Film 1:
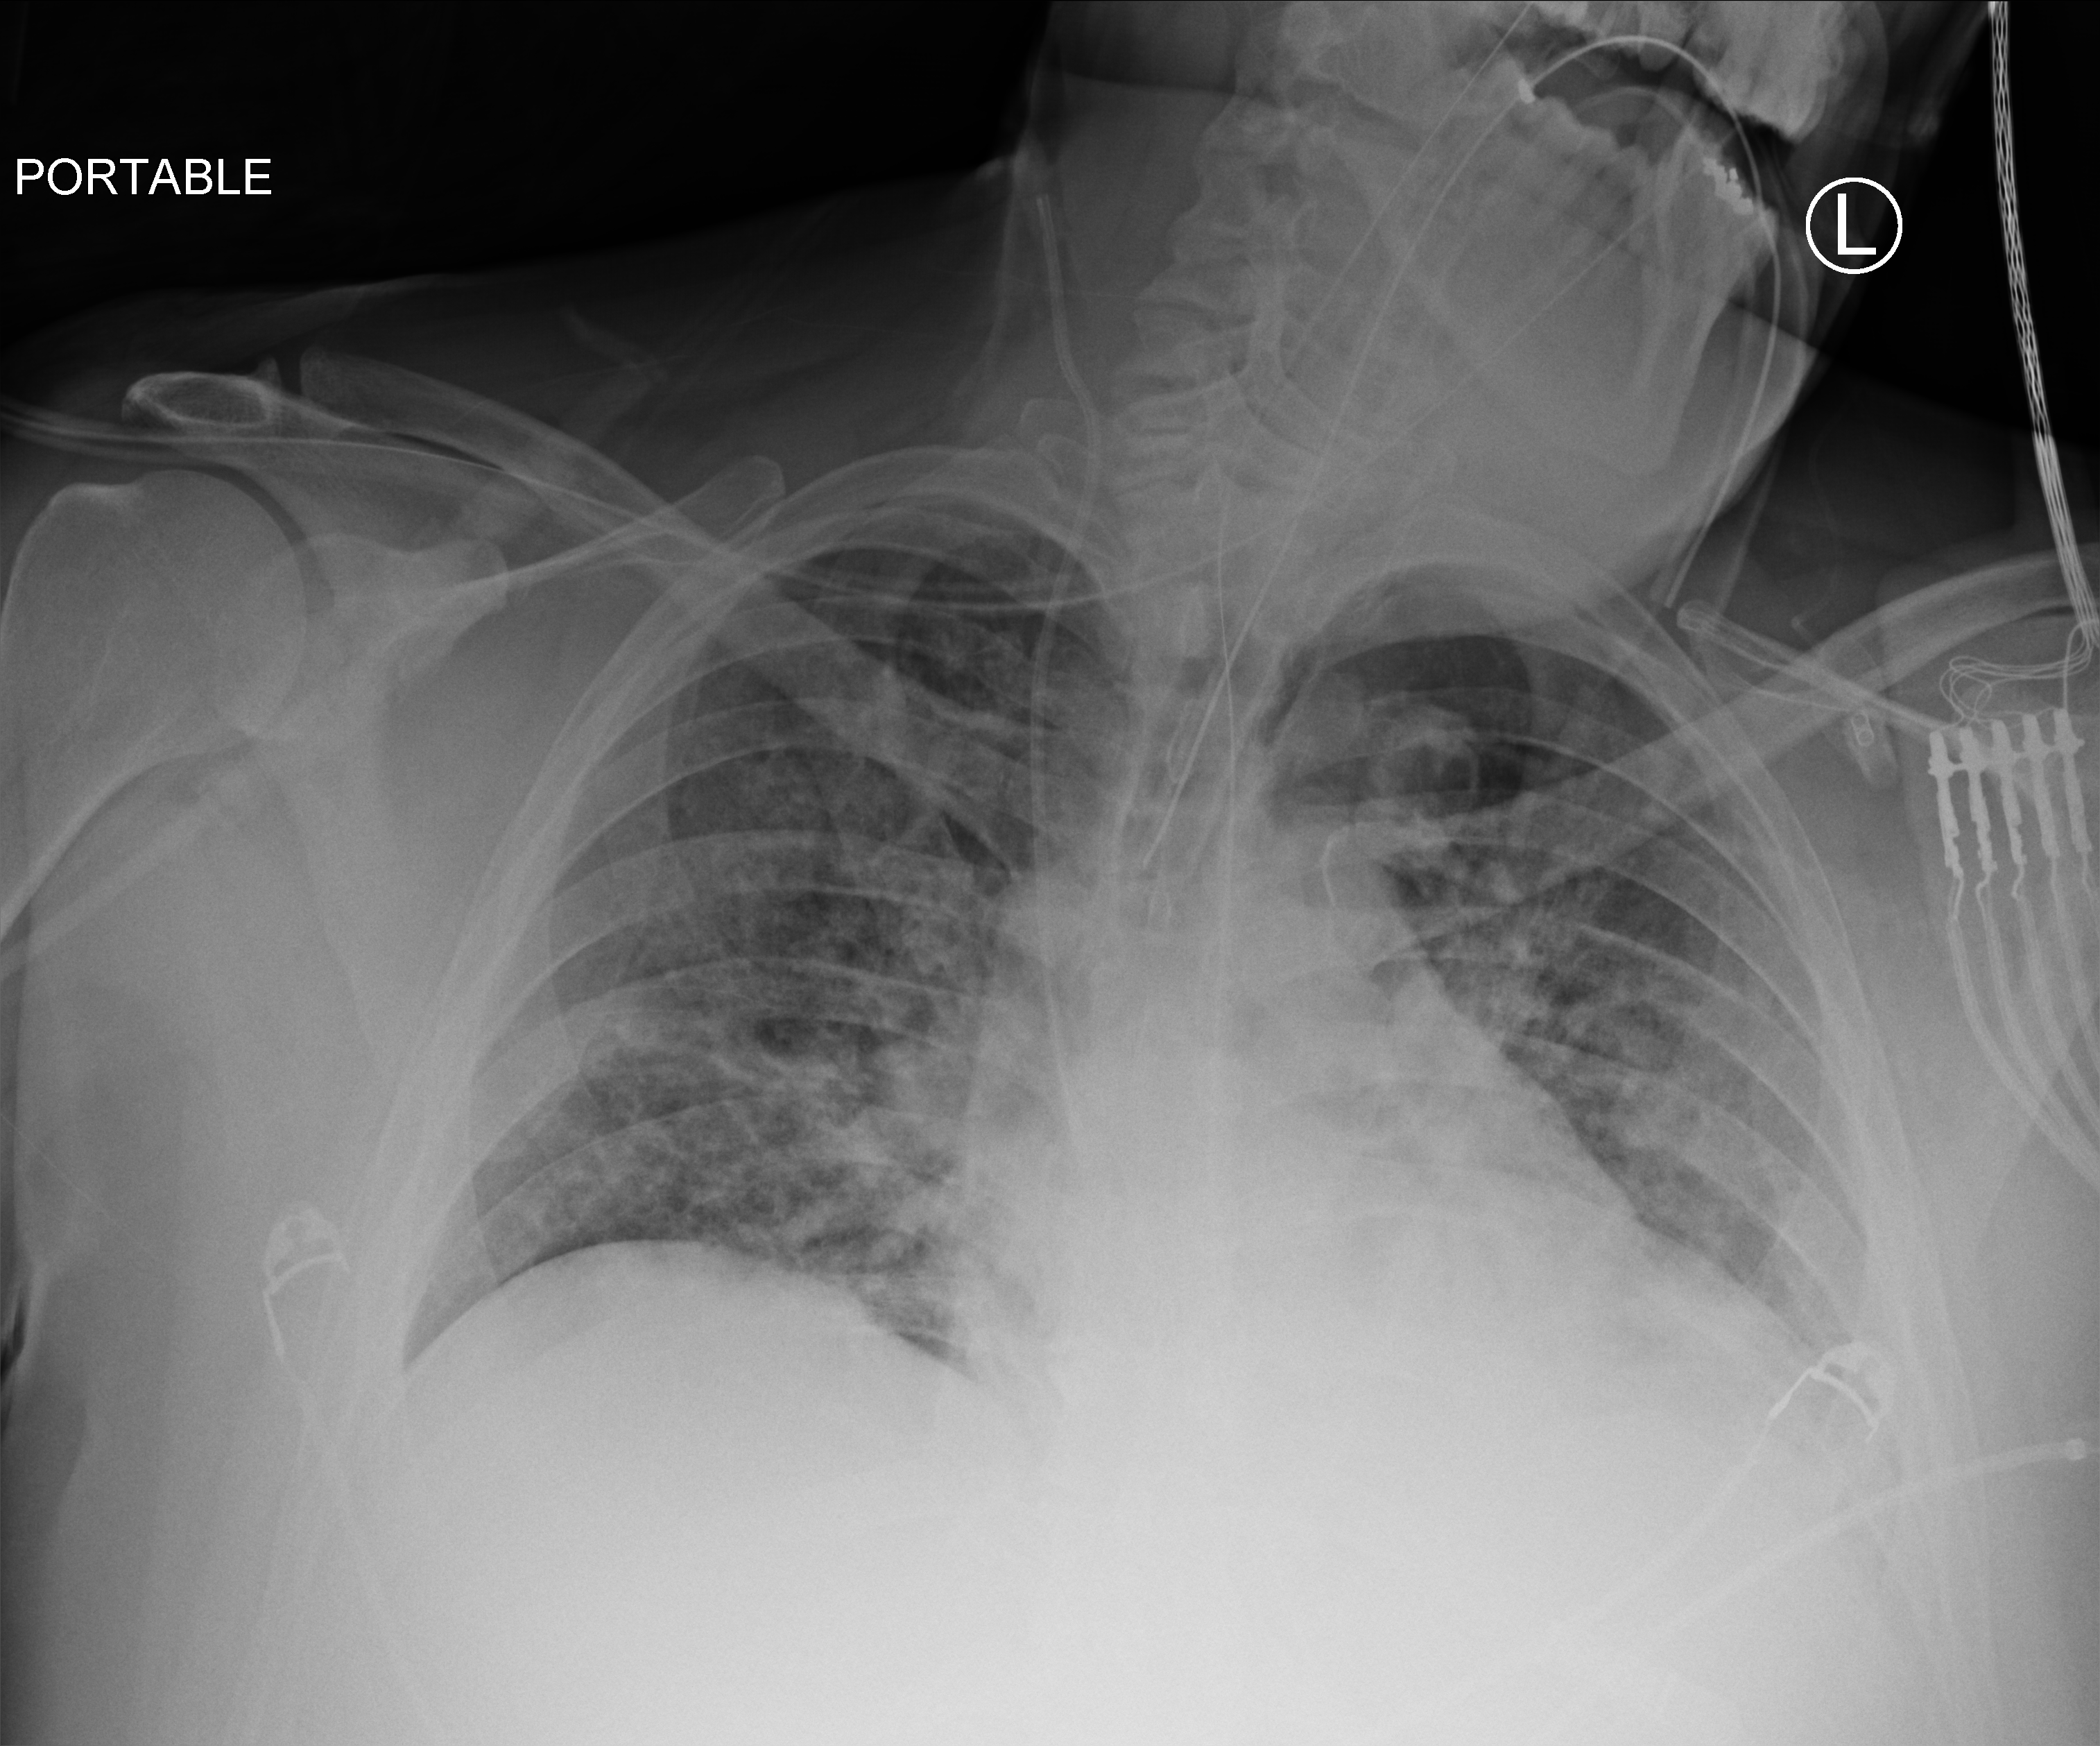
Chest X-ray, frontal view.
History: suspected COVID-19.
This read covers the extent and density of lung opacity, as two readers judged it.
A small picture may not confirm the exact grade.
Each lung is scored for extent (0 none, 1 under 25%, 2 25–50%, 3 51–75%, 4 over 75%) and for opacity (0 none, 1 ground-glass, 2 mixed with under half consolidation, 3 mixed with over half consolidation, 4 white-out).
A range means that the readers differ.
Right lung extent 3–4, opacity 1–2; left lung extent 3–4, opacity 1–2. Mean totals: extent 7 of 8, opacity 3 of 8.
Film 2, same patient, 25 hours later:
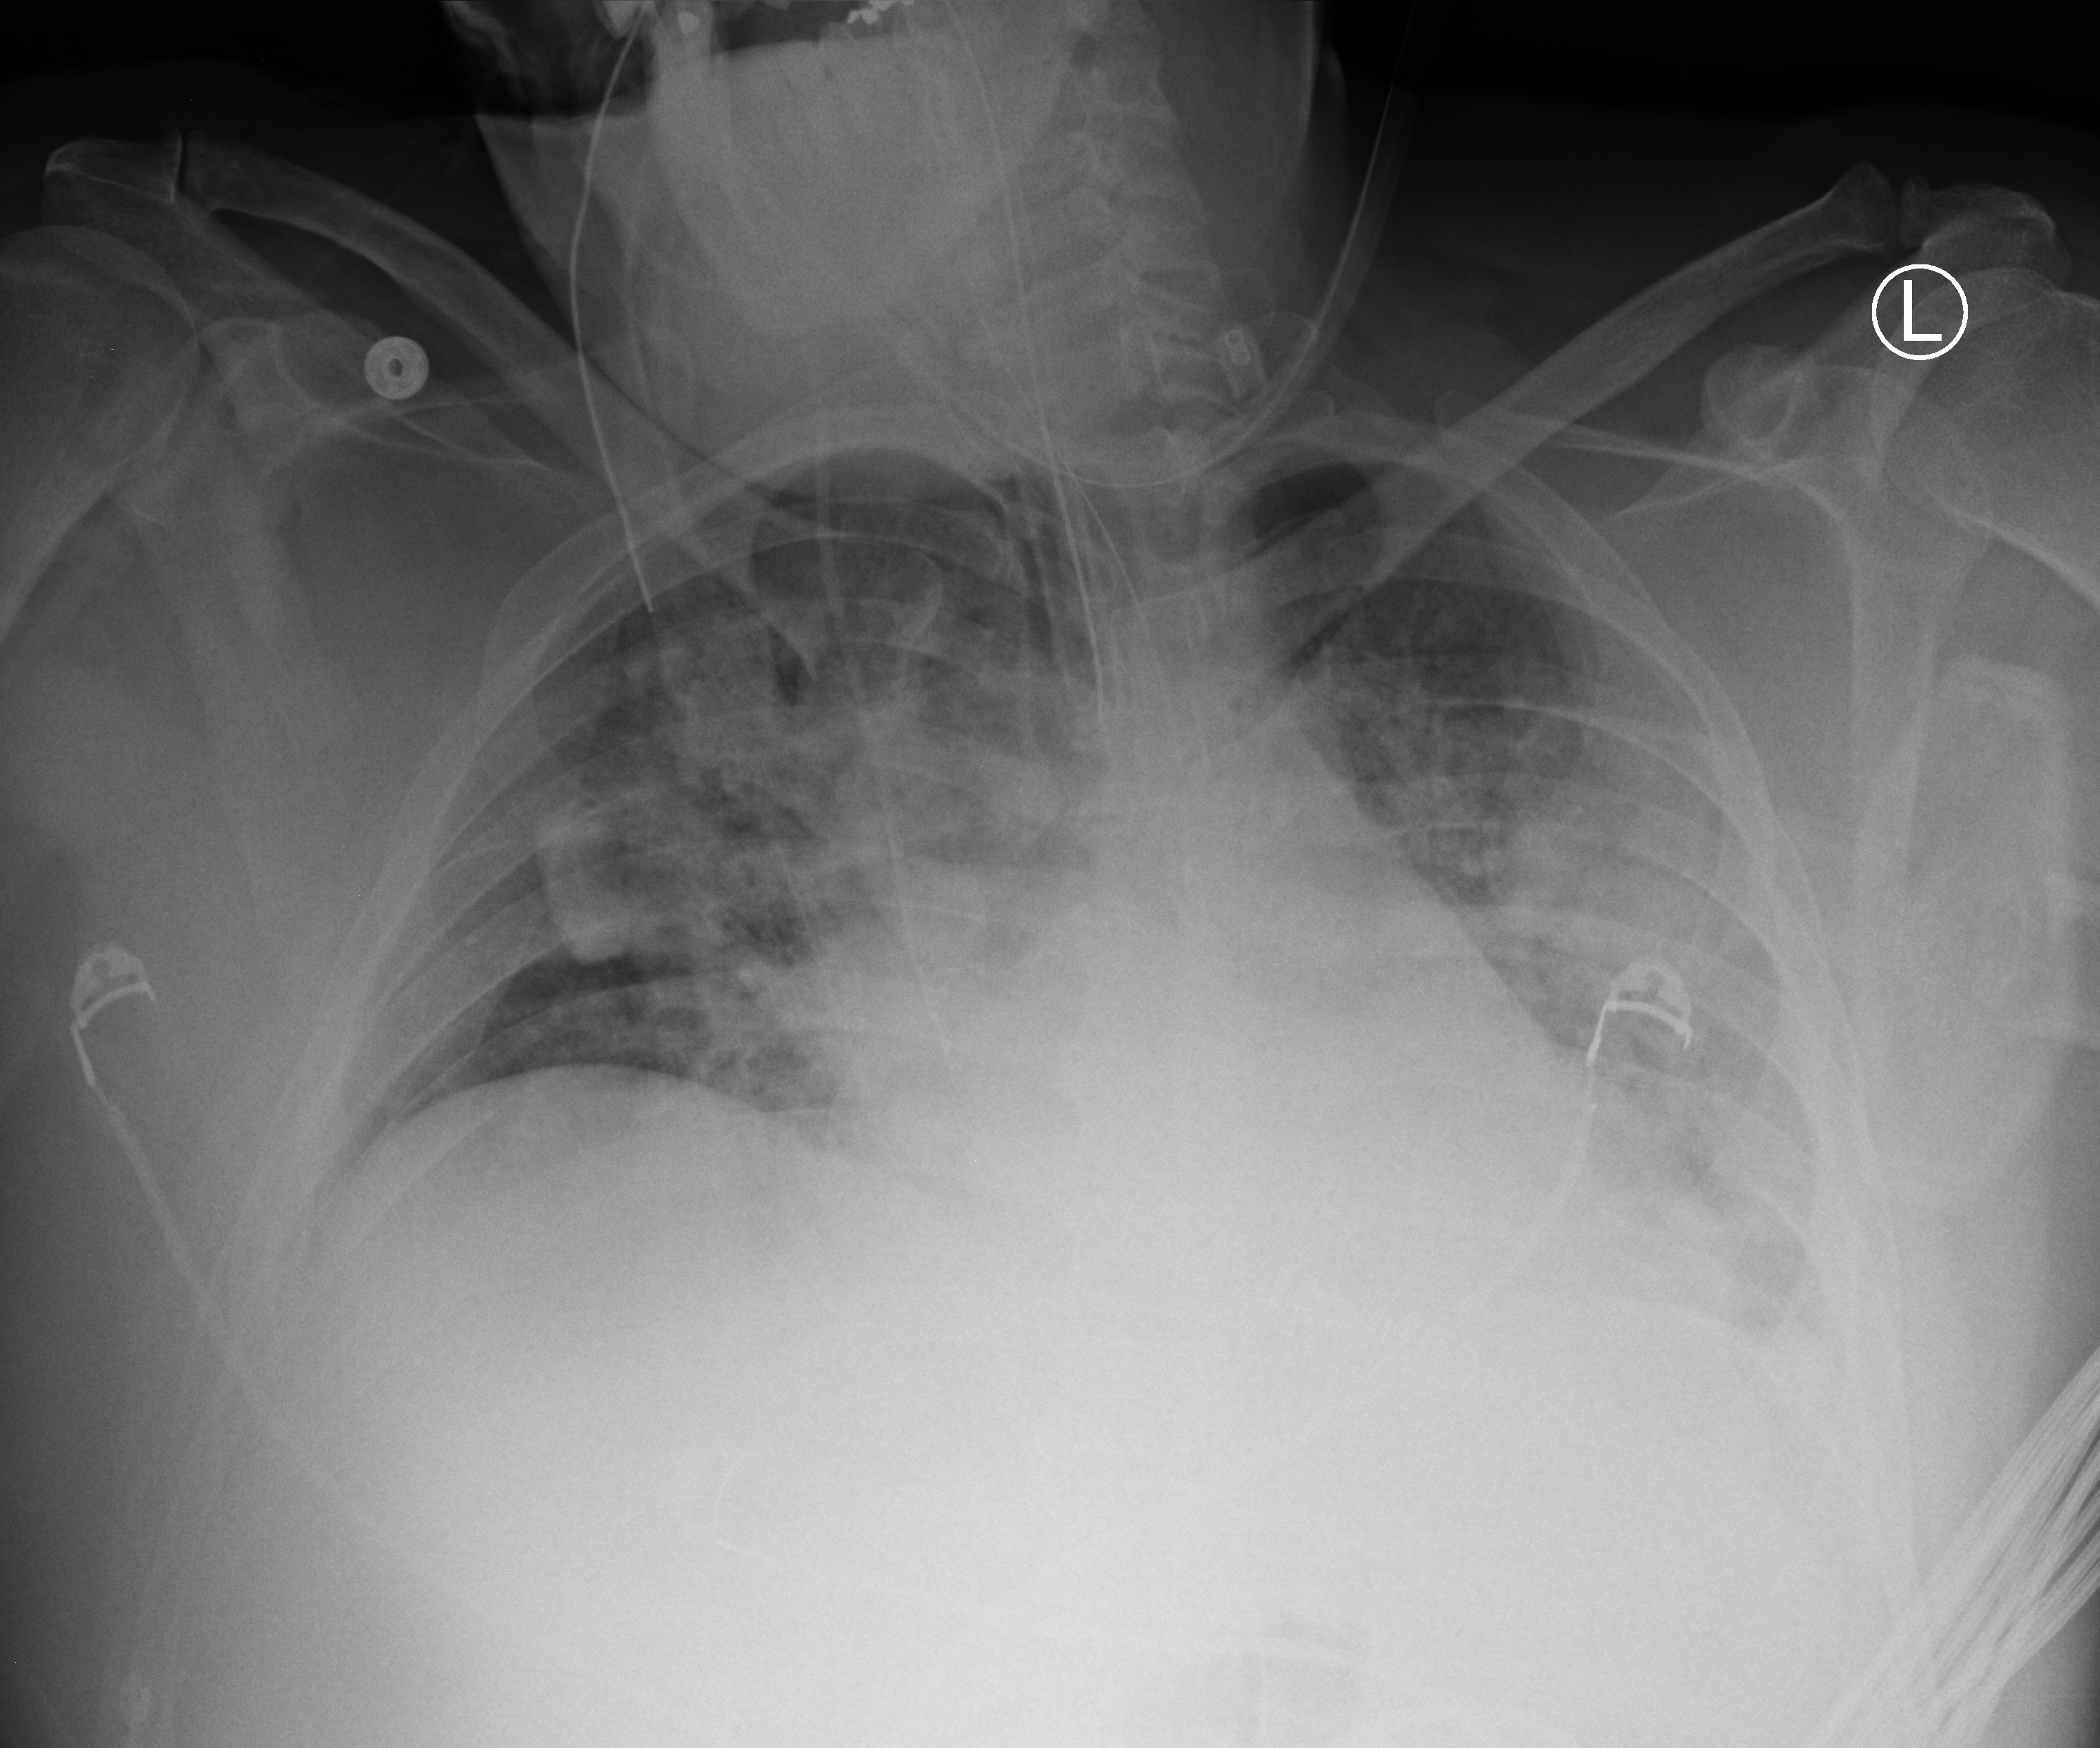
Right lung extent 3–4, opacity 1–2; left lung extent 3–4, opacity 1–2. Mean totals: extent 7 of 8, opacity 3 of 8.
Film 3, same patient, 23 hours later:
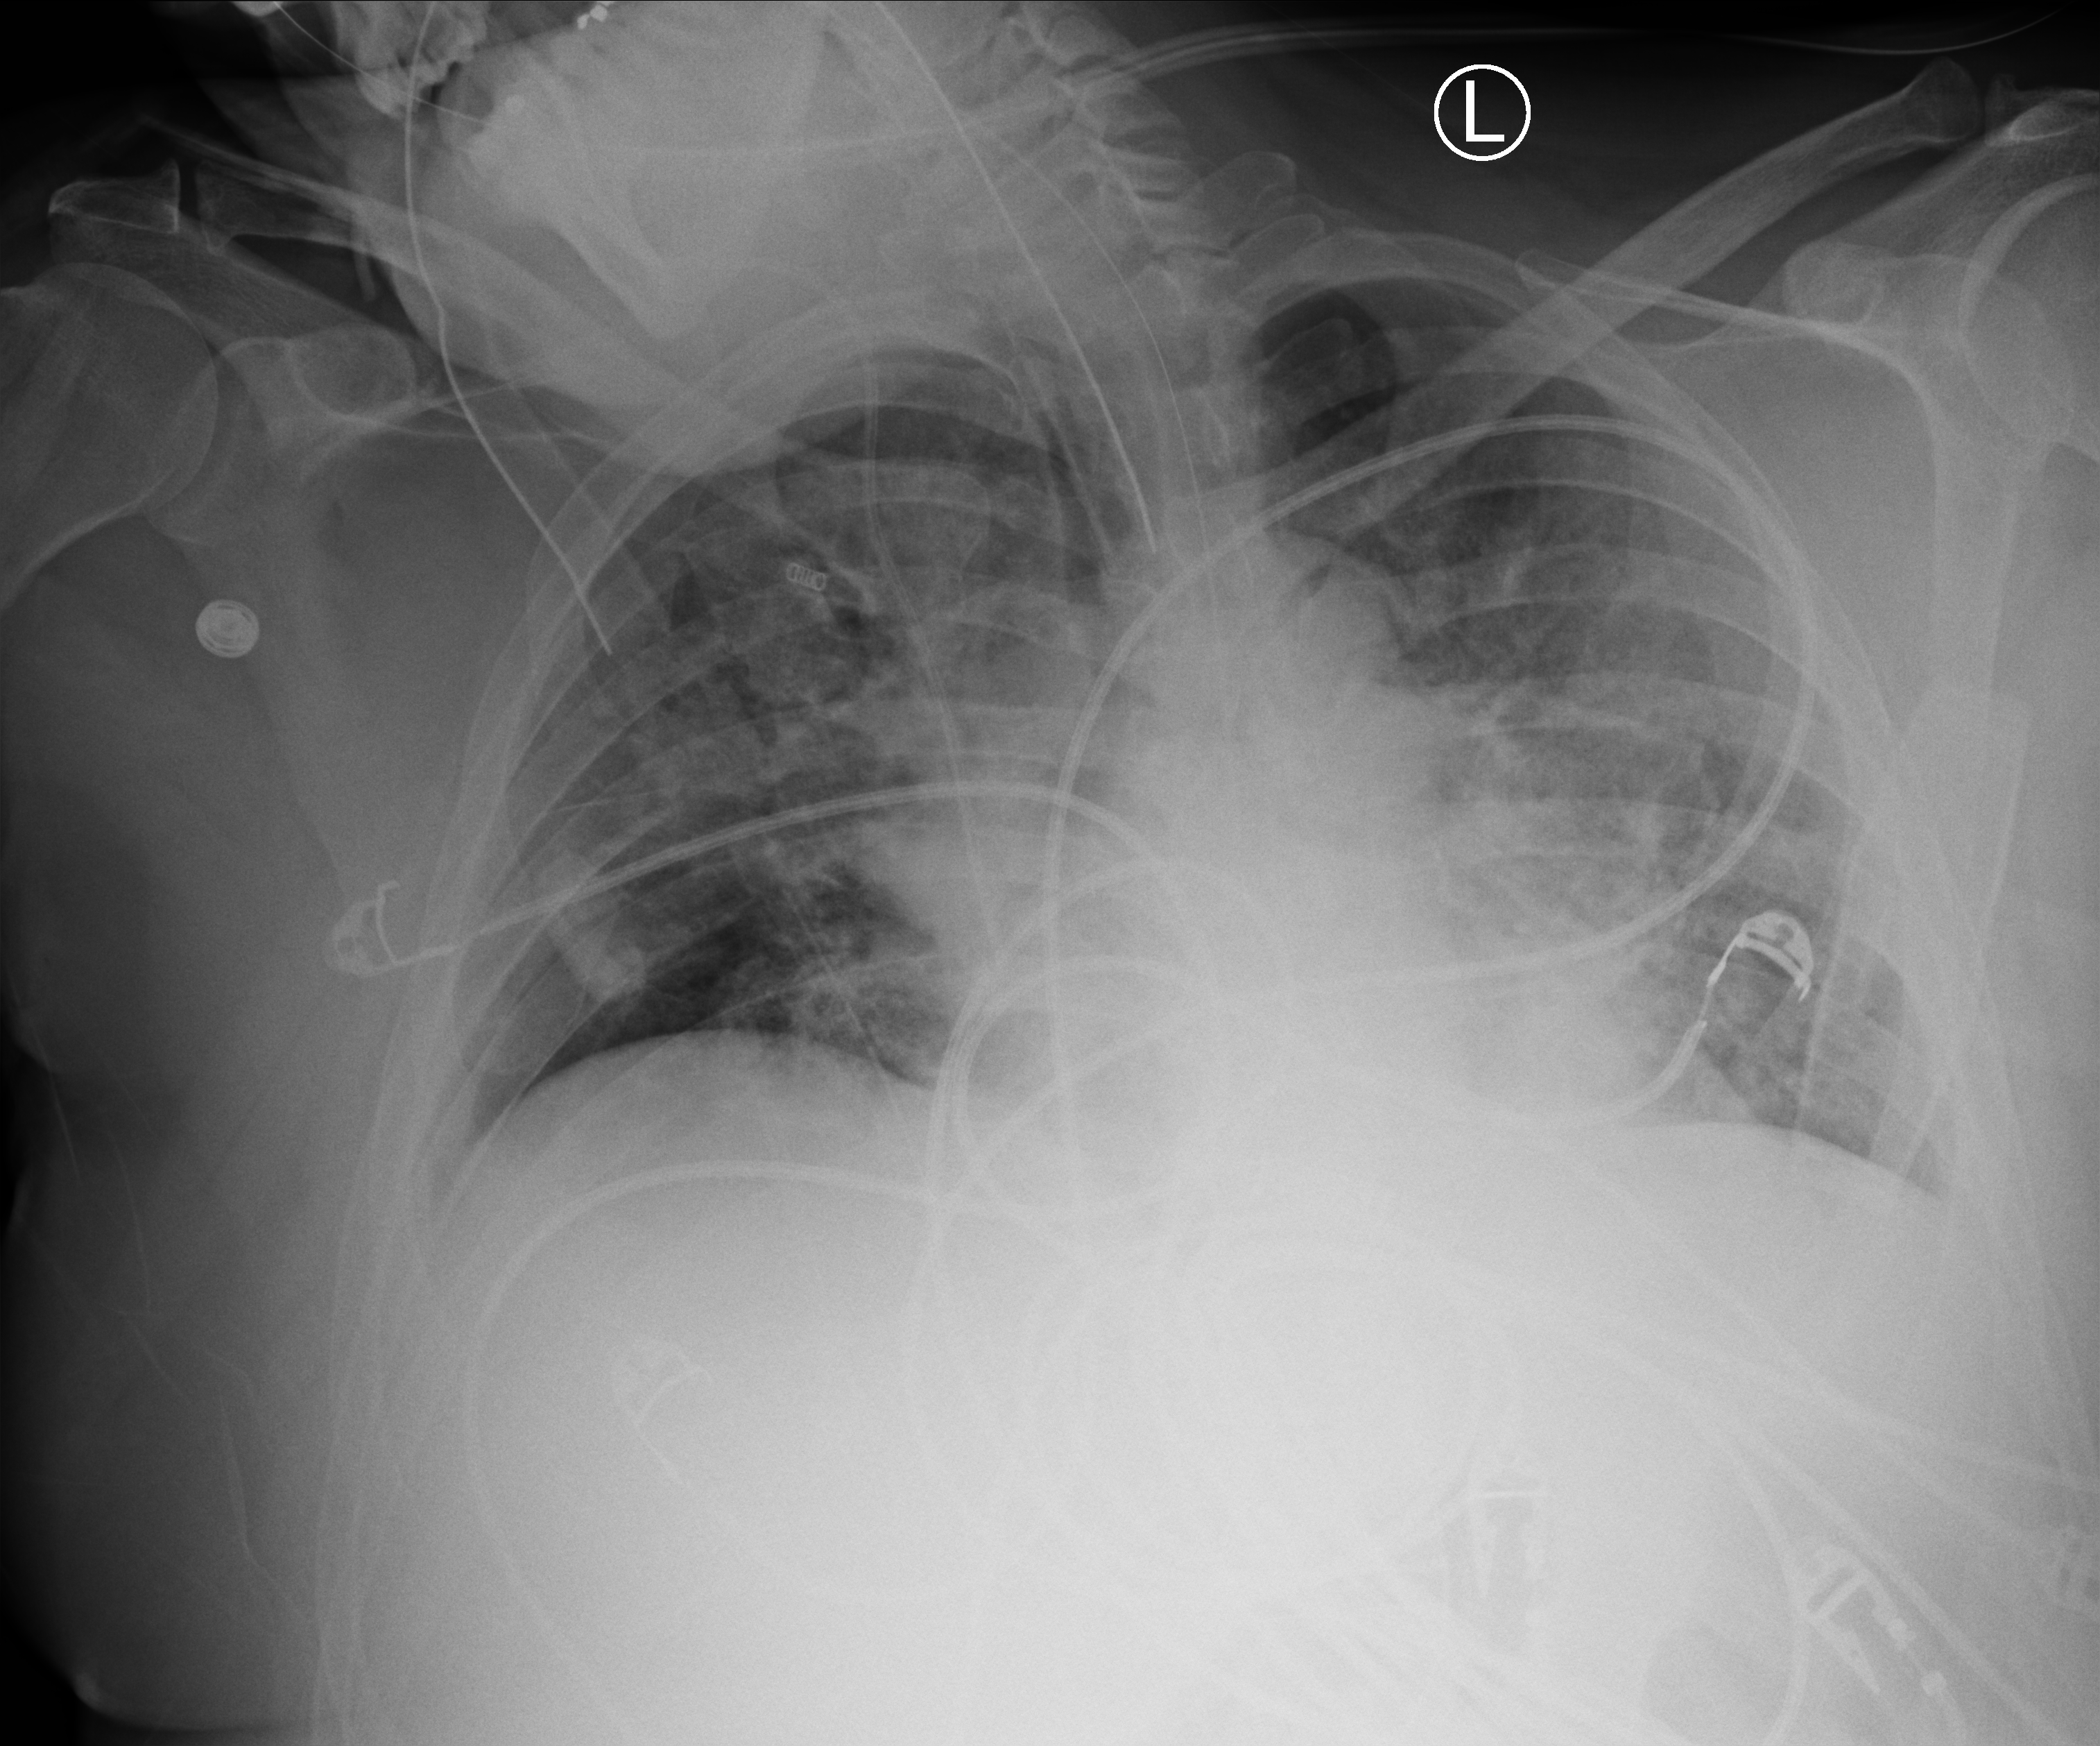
Right lung extent 3–4, opacity 1–2; left lung extent 3–4, opacity 1–2. Mean totals: extent 7 of 8, opacity 3 of 8.
Mean total extent is 7 of 8 on both the first and the last film.